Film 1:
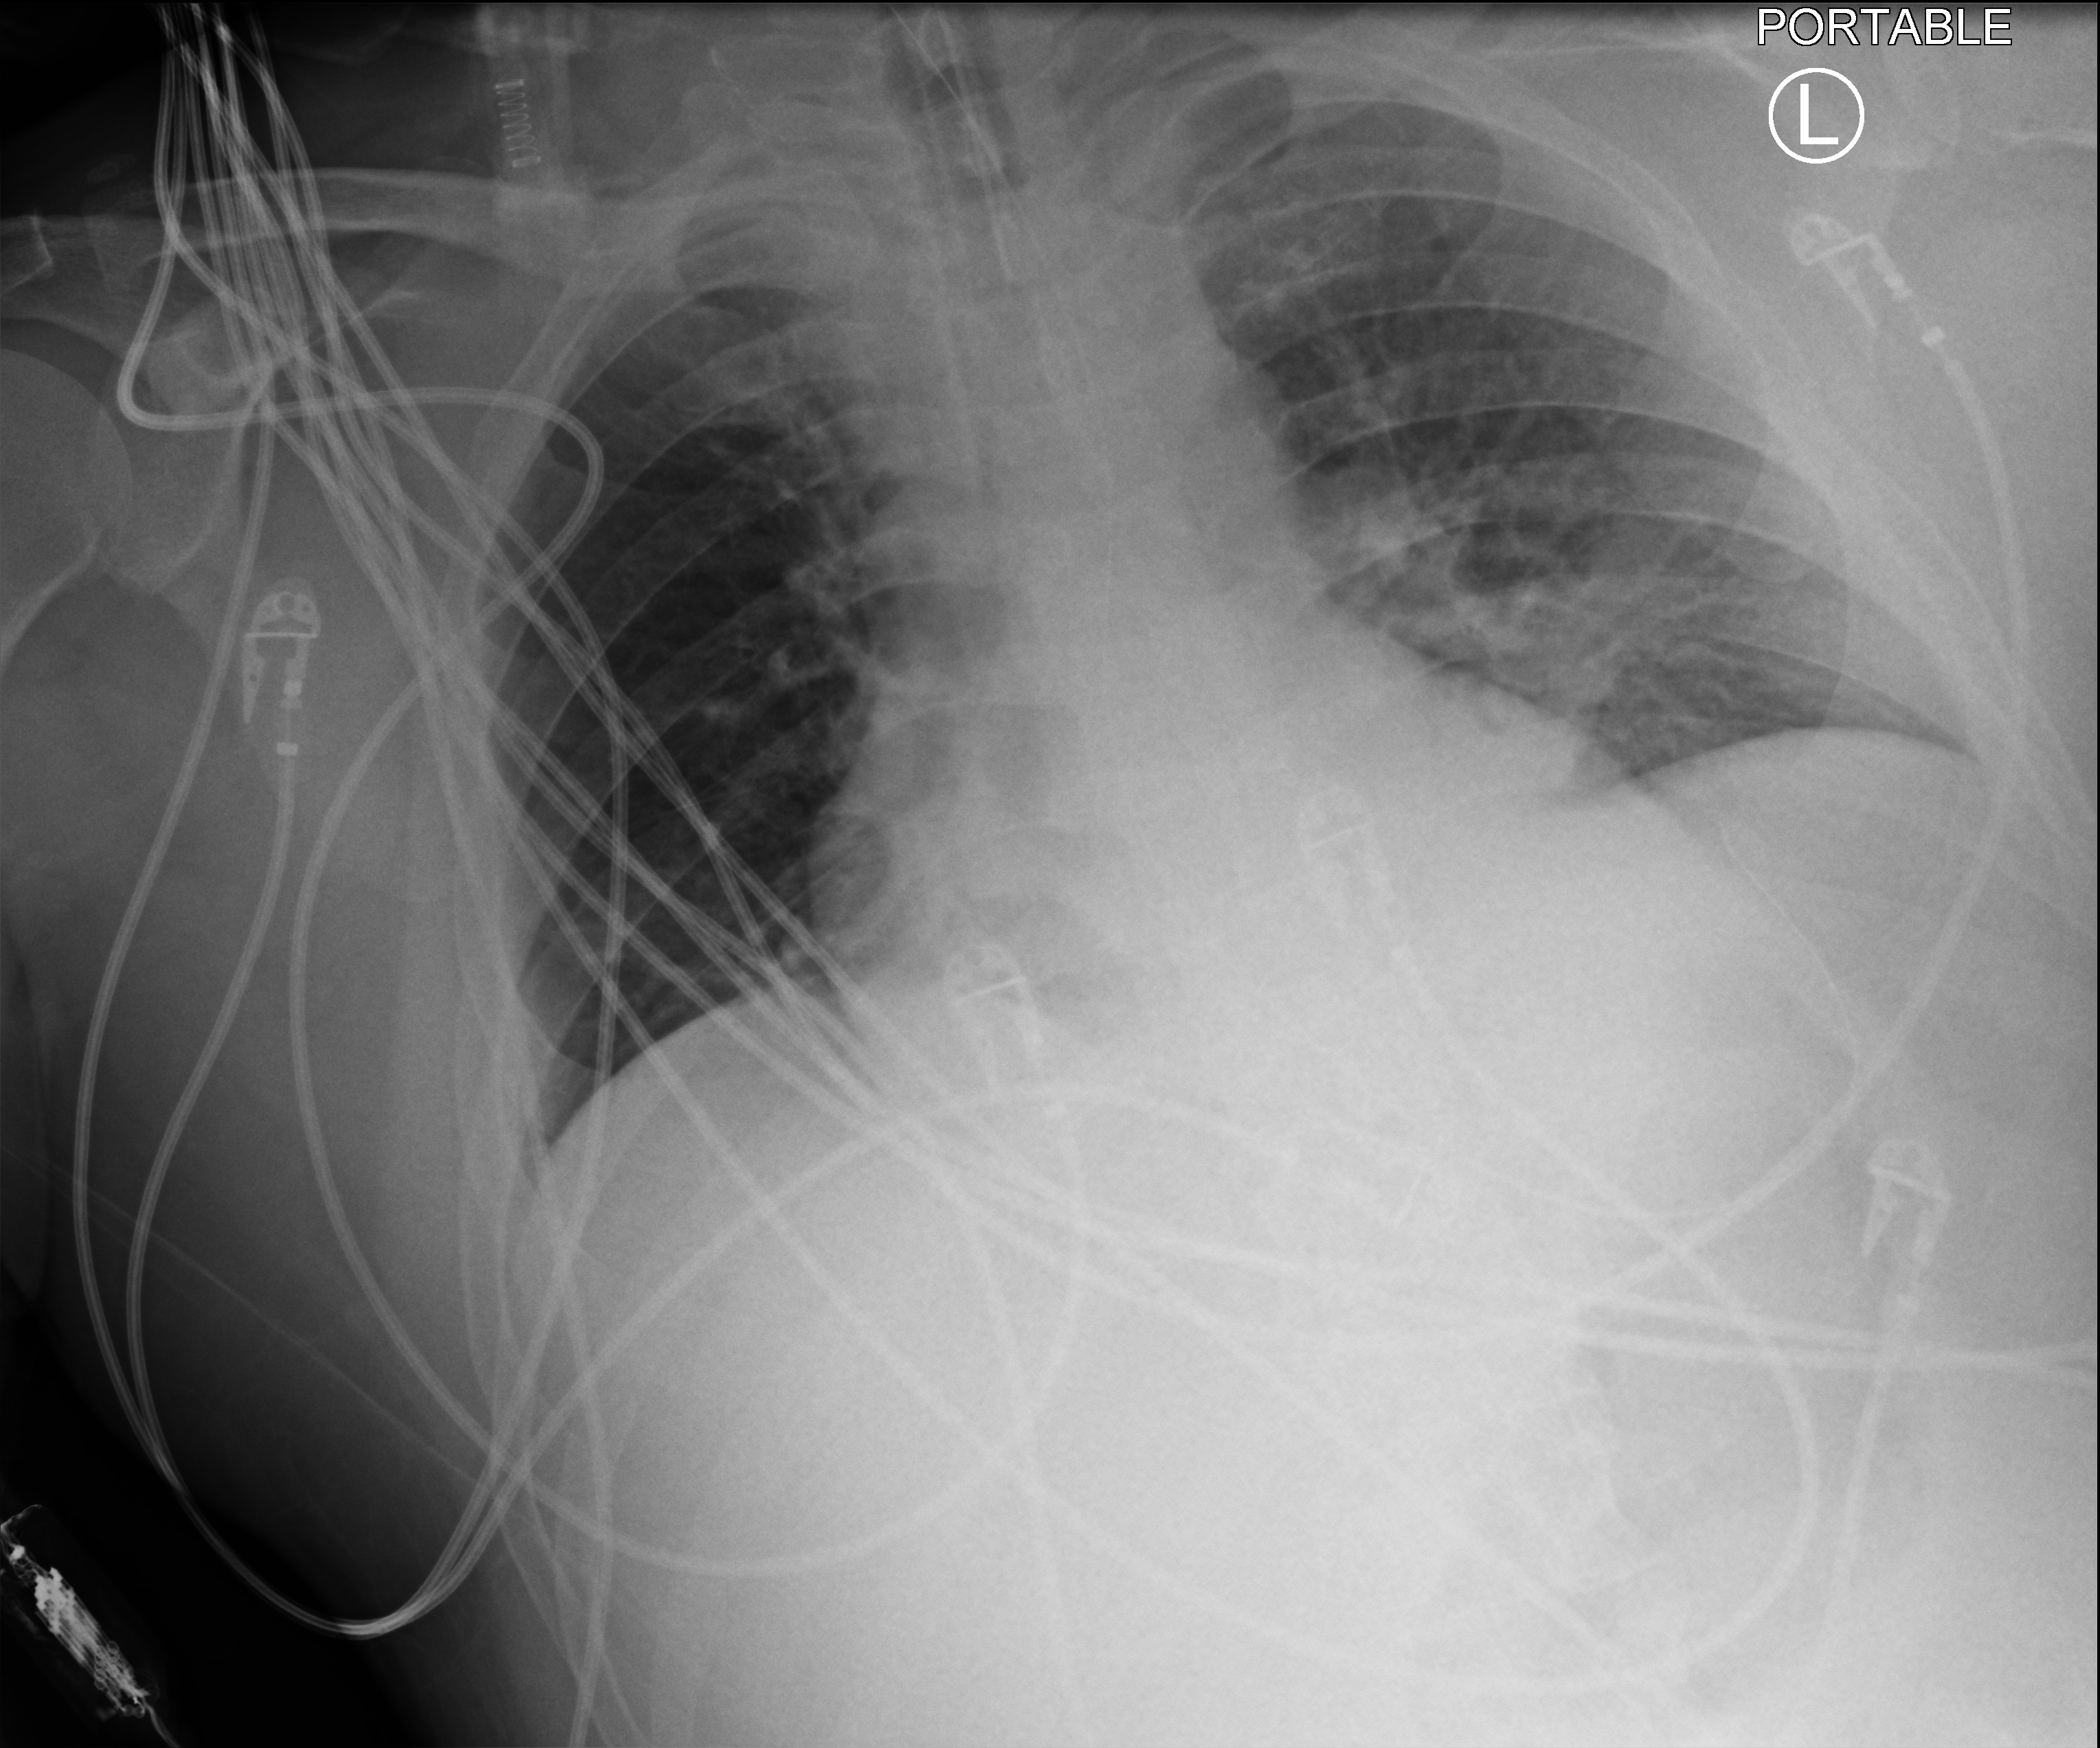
Chest X-ray, frontal view.
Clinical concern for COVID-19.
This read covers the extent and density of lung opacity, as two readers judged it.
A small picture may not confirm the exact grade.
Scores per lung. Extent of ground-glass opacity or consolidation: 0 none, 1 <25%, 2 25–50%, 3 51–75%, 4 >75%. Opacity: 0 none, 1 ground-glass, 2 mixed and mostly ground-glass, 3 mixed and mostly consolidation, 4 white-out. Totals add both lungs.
Reader 1: extent right 0, left 1 (total 1); opacity right 0, left 1 (total 1).
Reader 2: extent right 0, left 3 (total 3); opacity right 0, left 2 (total 2).
Note: nasogastric tube check.
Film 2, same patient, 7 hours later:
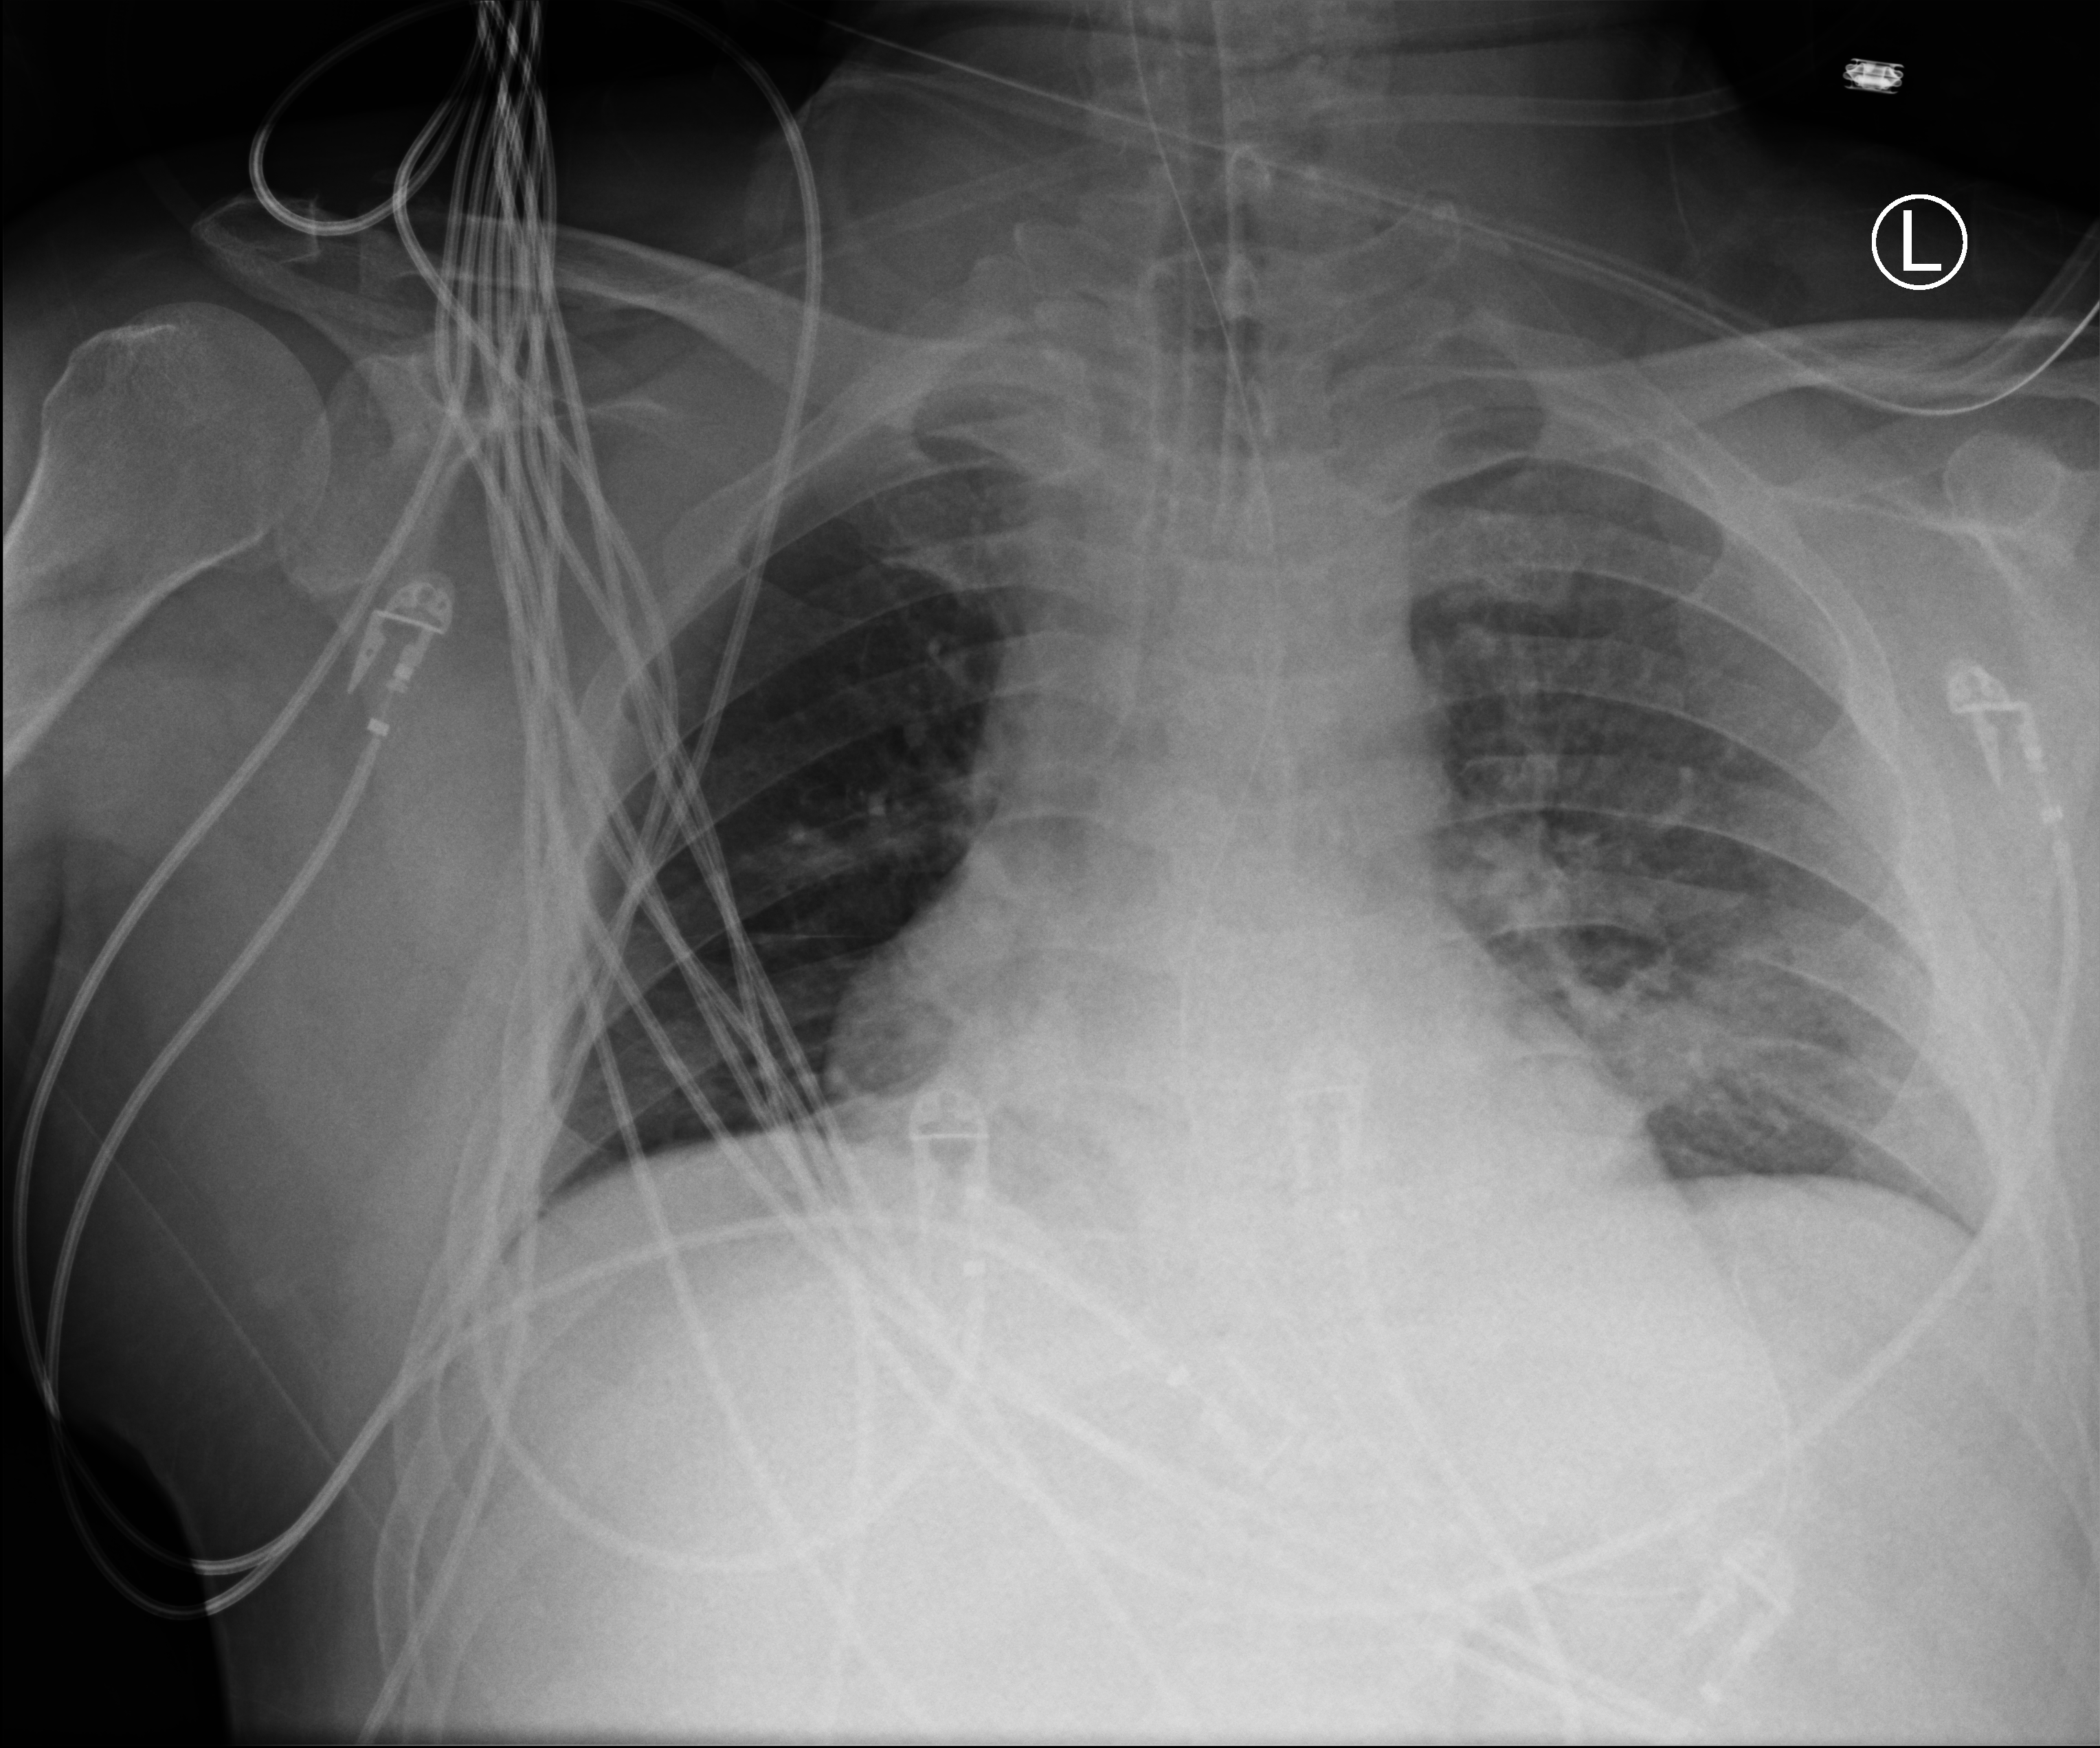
Reader 1: extent right 0, left 1 (total 1); opacity right 0, left 1 (total 1).
Reader 2: extent right 0, left 3 (total 3); opacity right 0, left 2 (total 2).
The first and last films have the same mean total extent, 2 of 8.